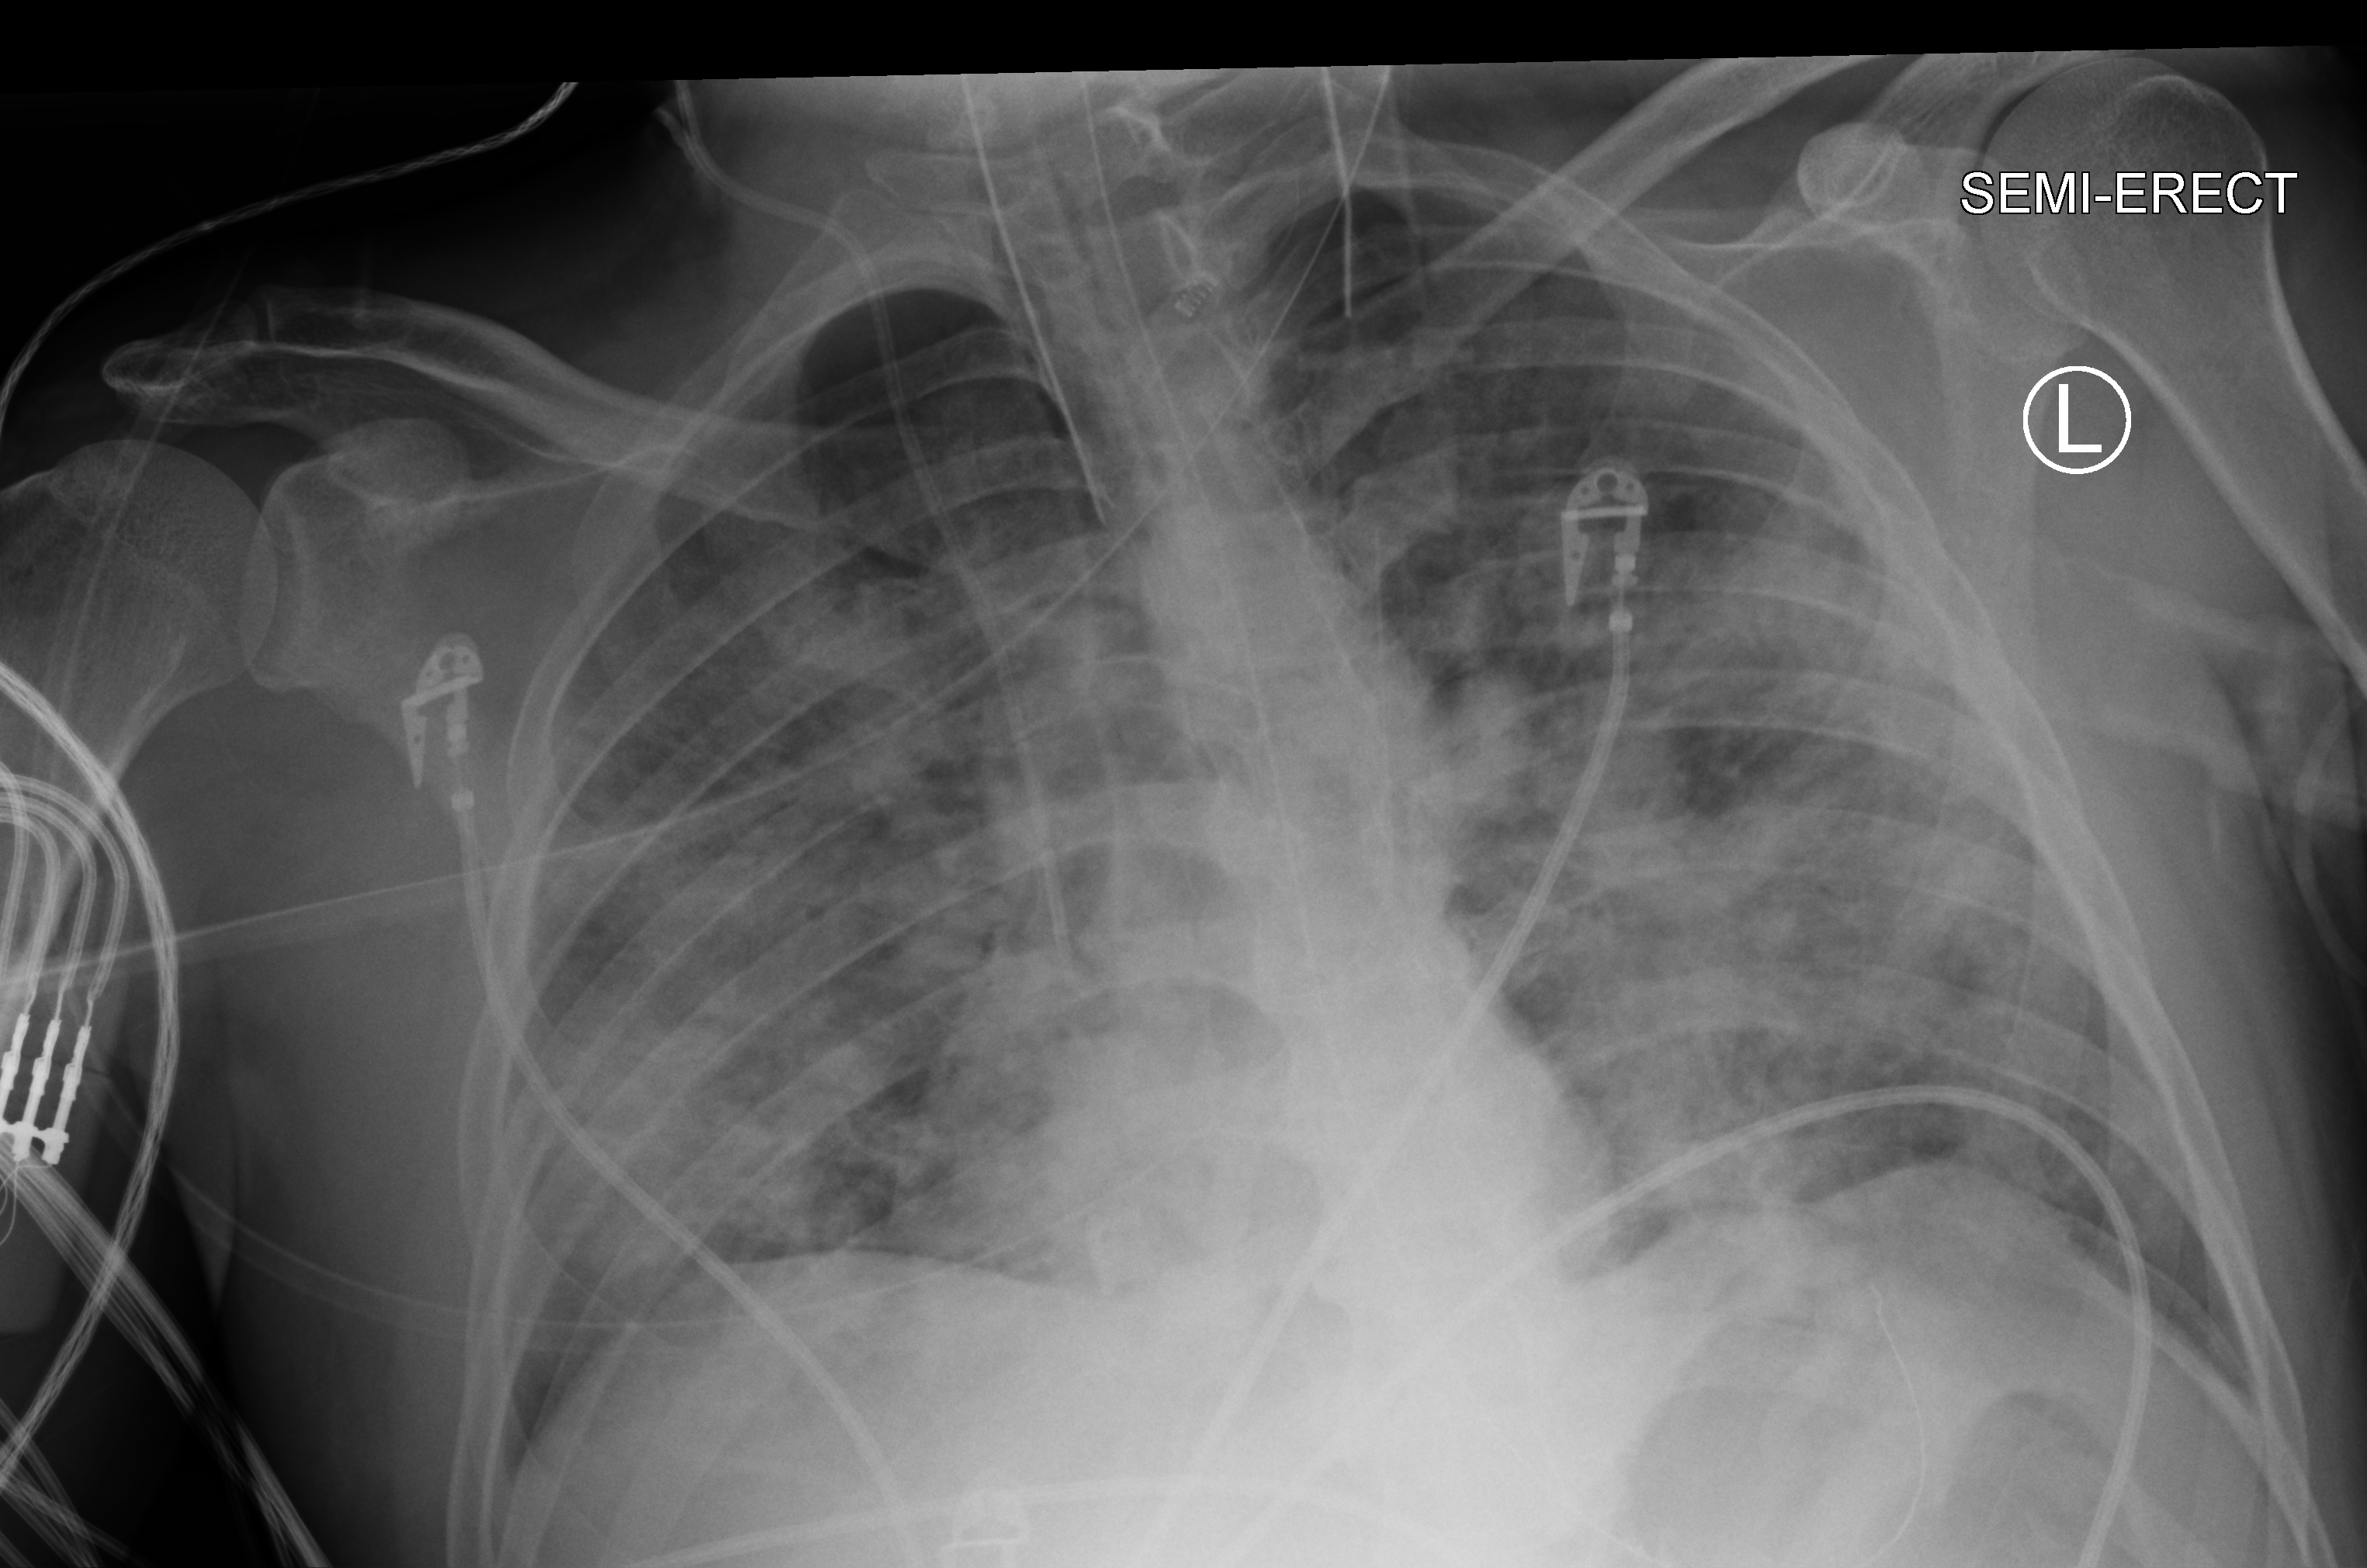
Frontal chest film.
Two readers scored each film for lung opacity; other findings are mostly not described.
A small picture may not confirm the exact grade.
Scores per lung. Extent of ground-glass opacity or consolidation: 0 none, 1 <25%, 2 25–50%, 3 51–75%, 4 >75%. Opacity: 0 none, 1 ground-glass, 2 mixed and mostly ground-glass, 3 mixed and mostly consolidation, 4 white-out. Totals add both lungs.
Reader 1: extent right 4, left 4 (total 8); opacity right 3, left 3 (total 6).
Reader 2: extent right 3, left 3 (total 6); opacity right 3, left 3 (total 6).